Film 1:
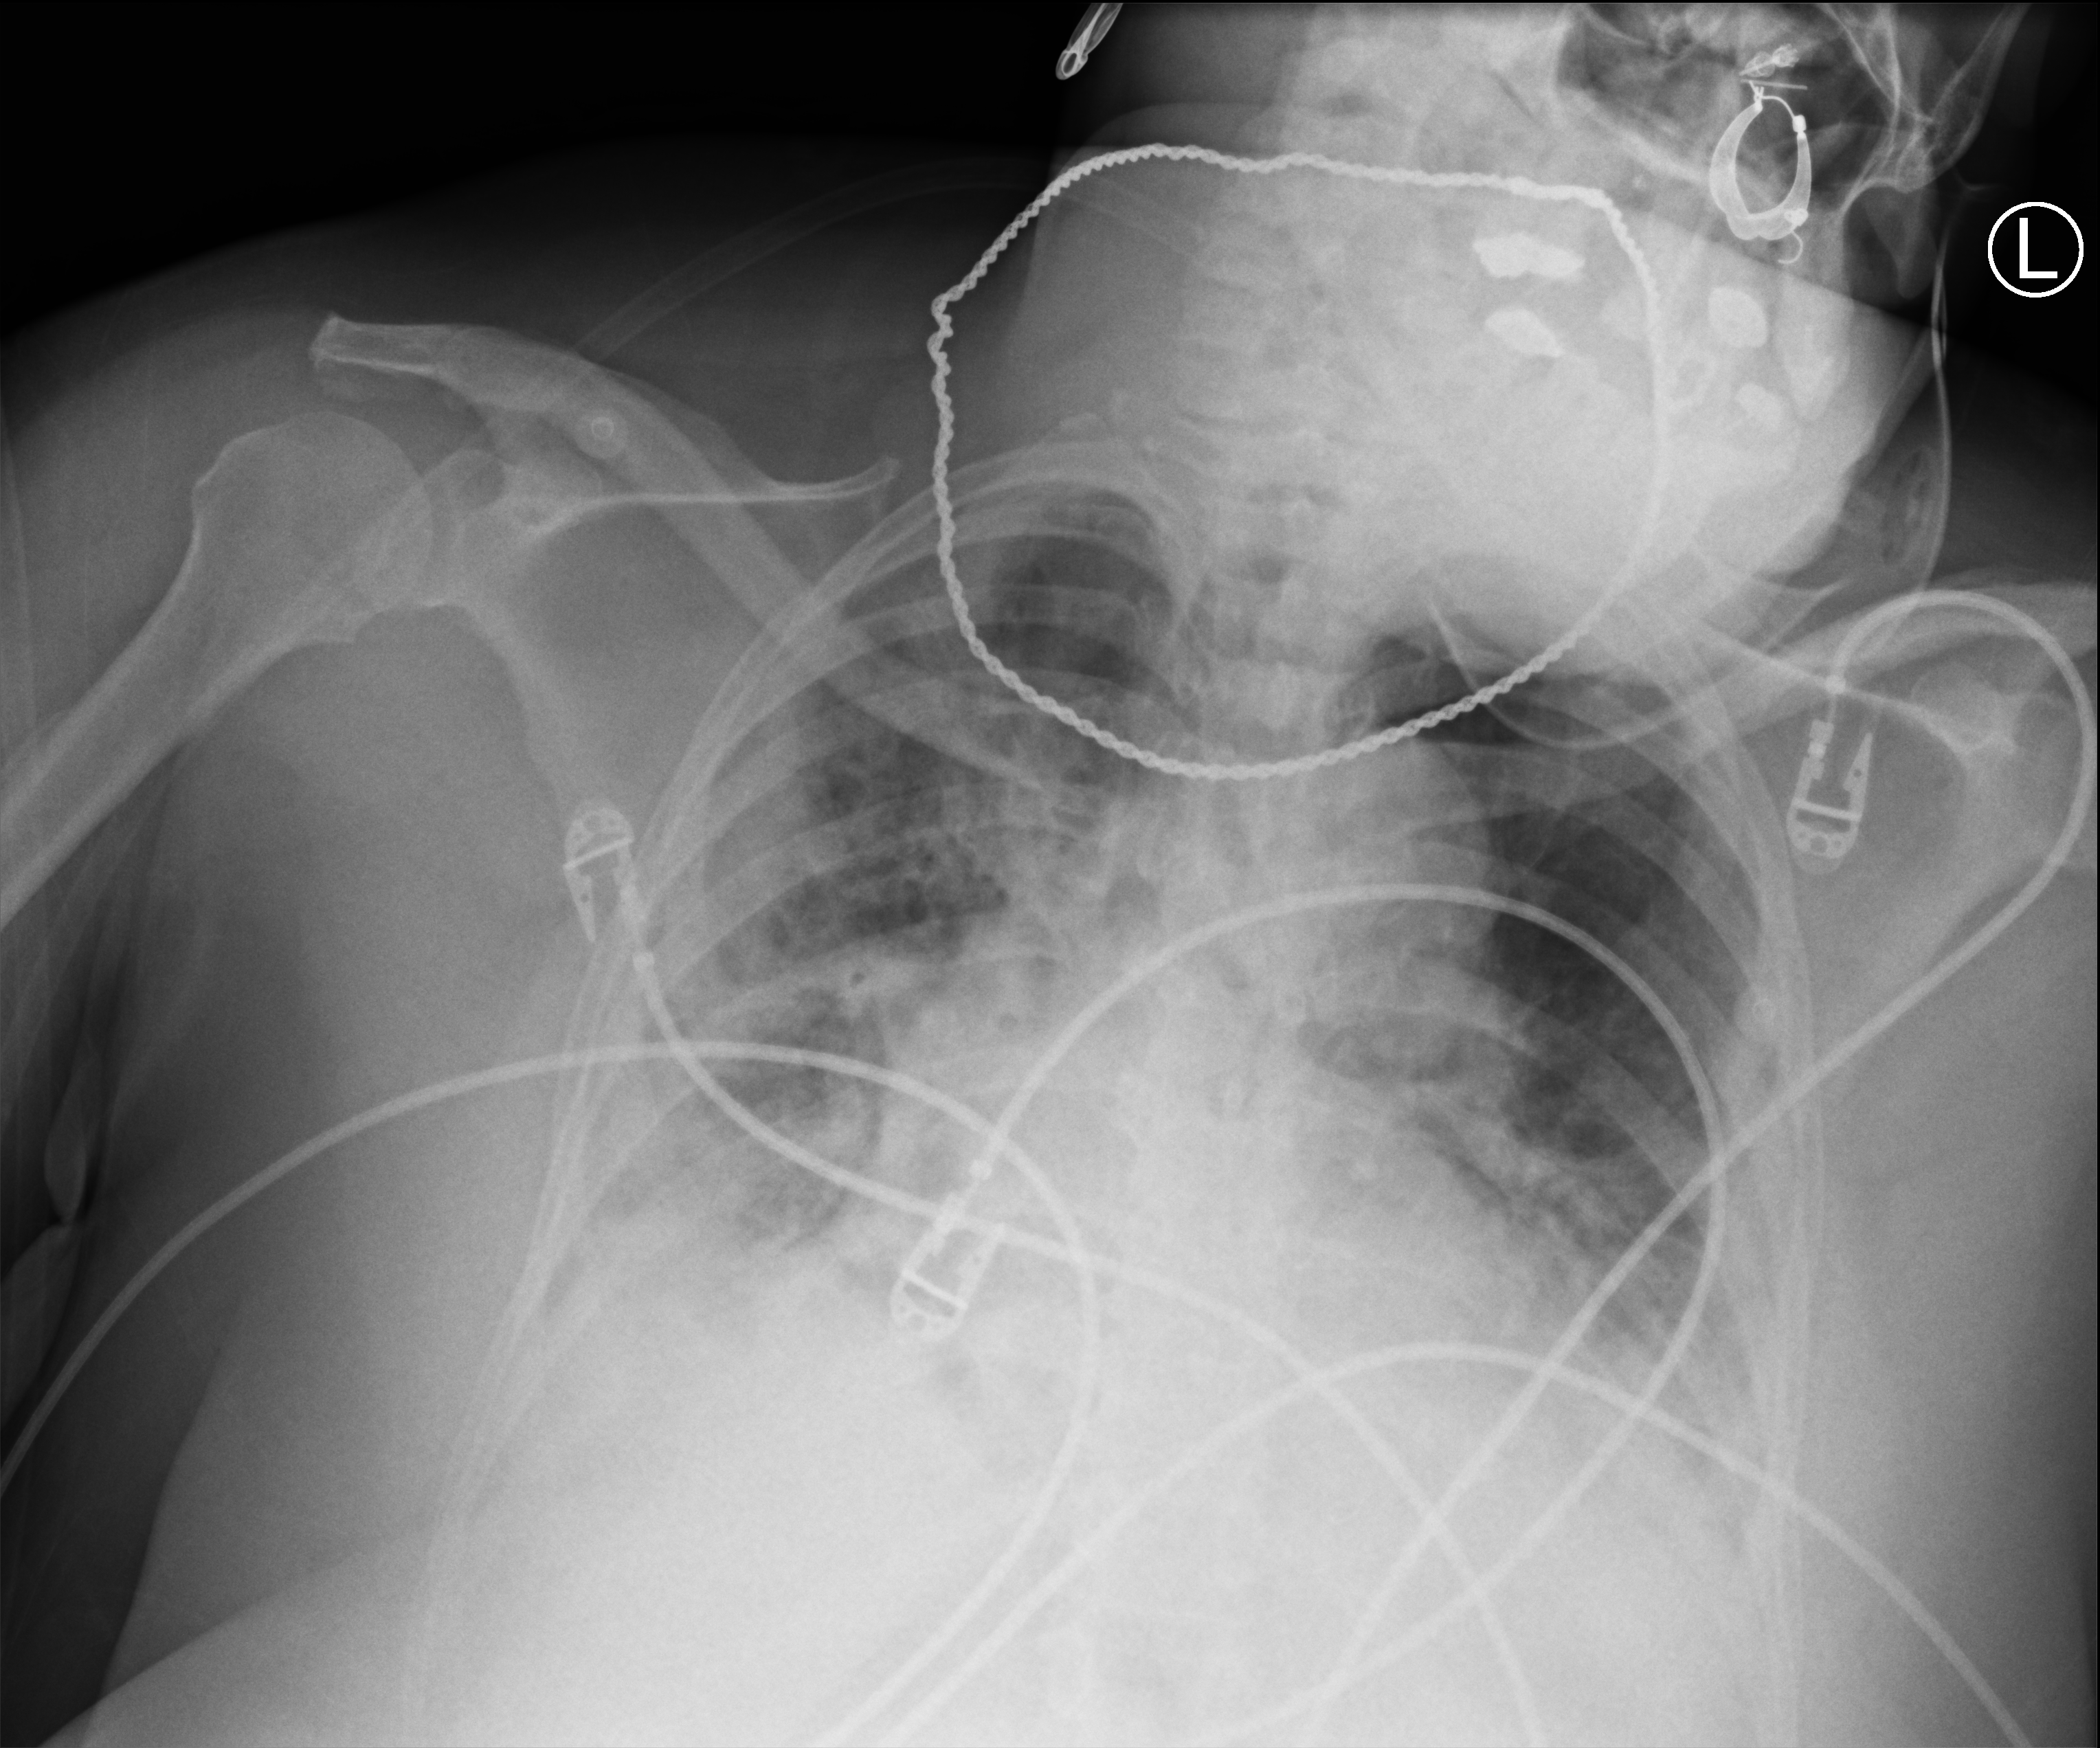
Frontal chest film.
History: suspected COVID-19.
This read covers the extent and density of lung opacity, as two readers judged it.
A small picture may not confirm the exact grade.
Right lung: mixed opacity, mostly consolidation, involving 51–75%. Left lung: mixed opacity, mostly consolidation, involving up to 50% (readers differ).
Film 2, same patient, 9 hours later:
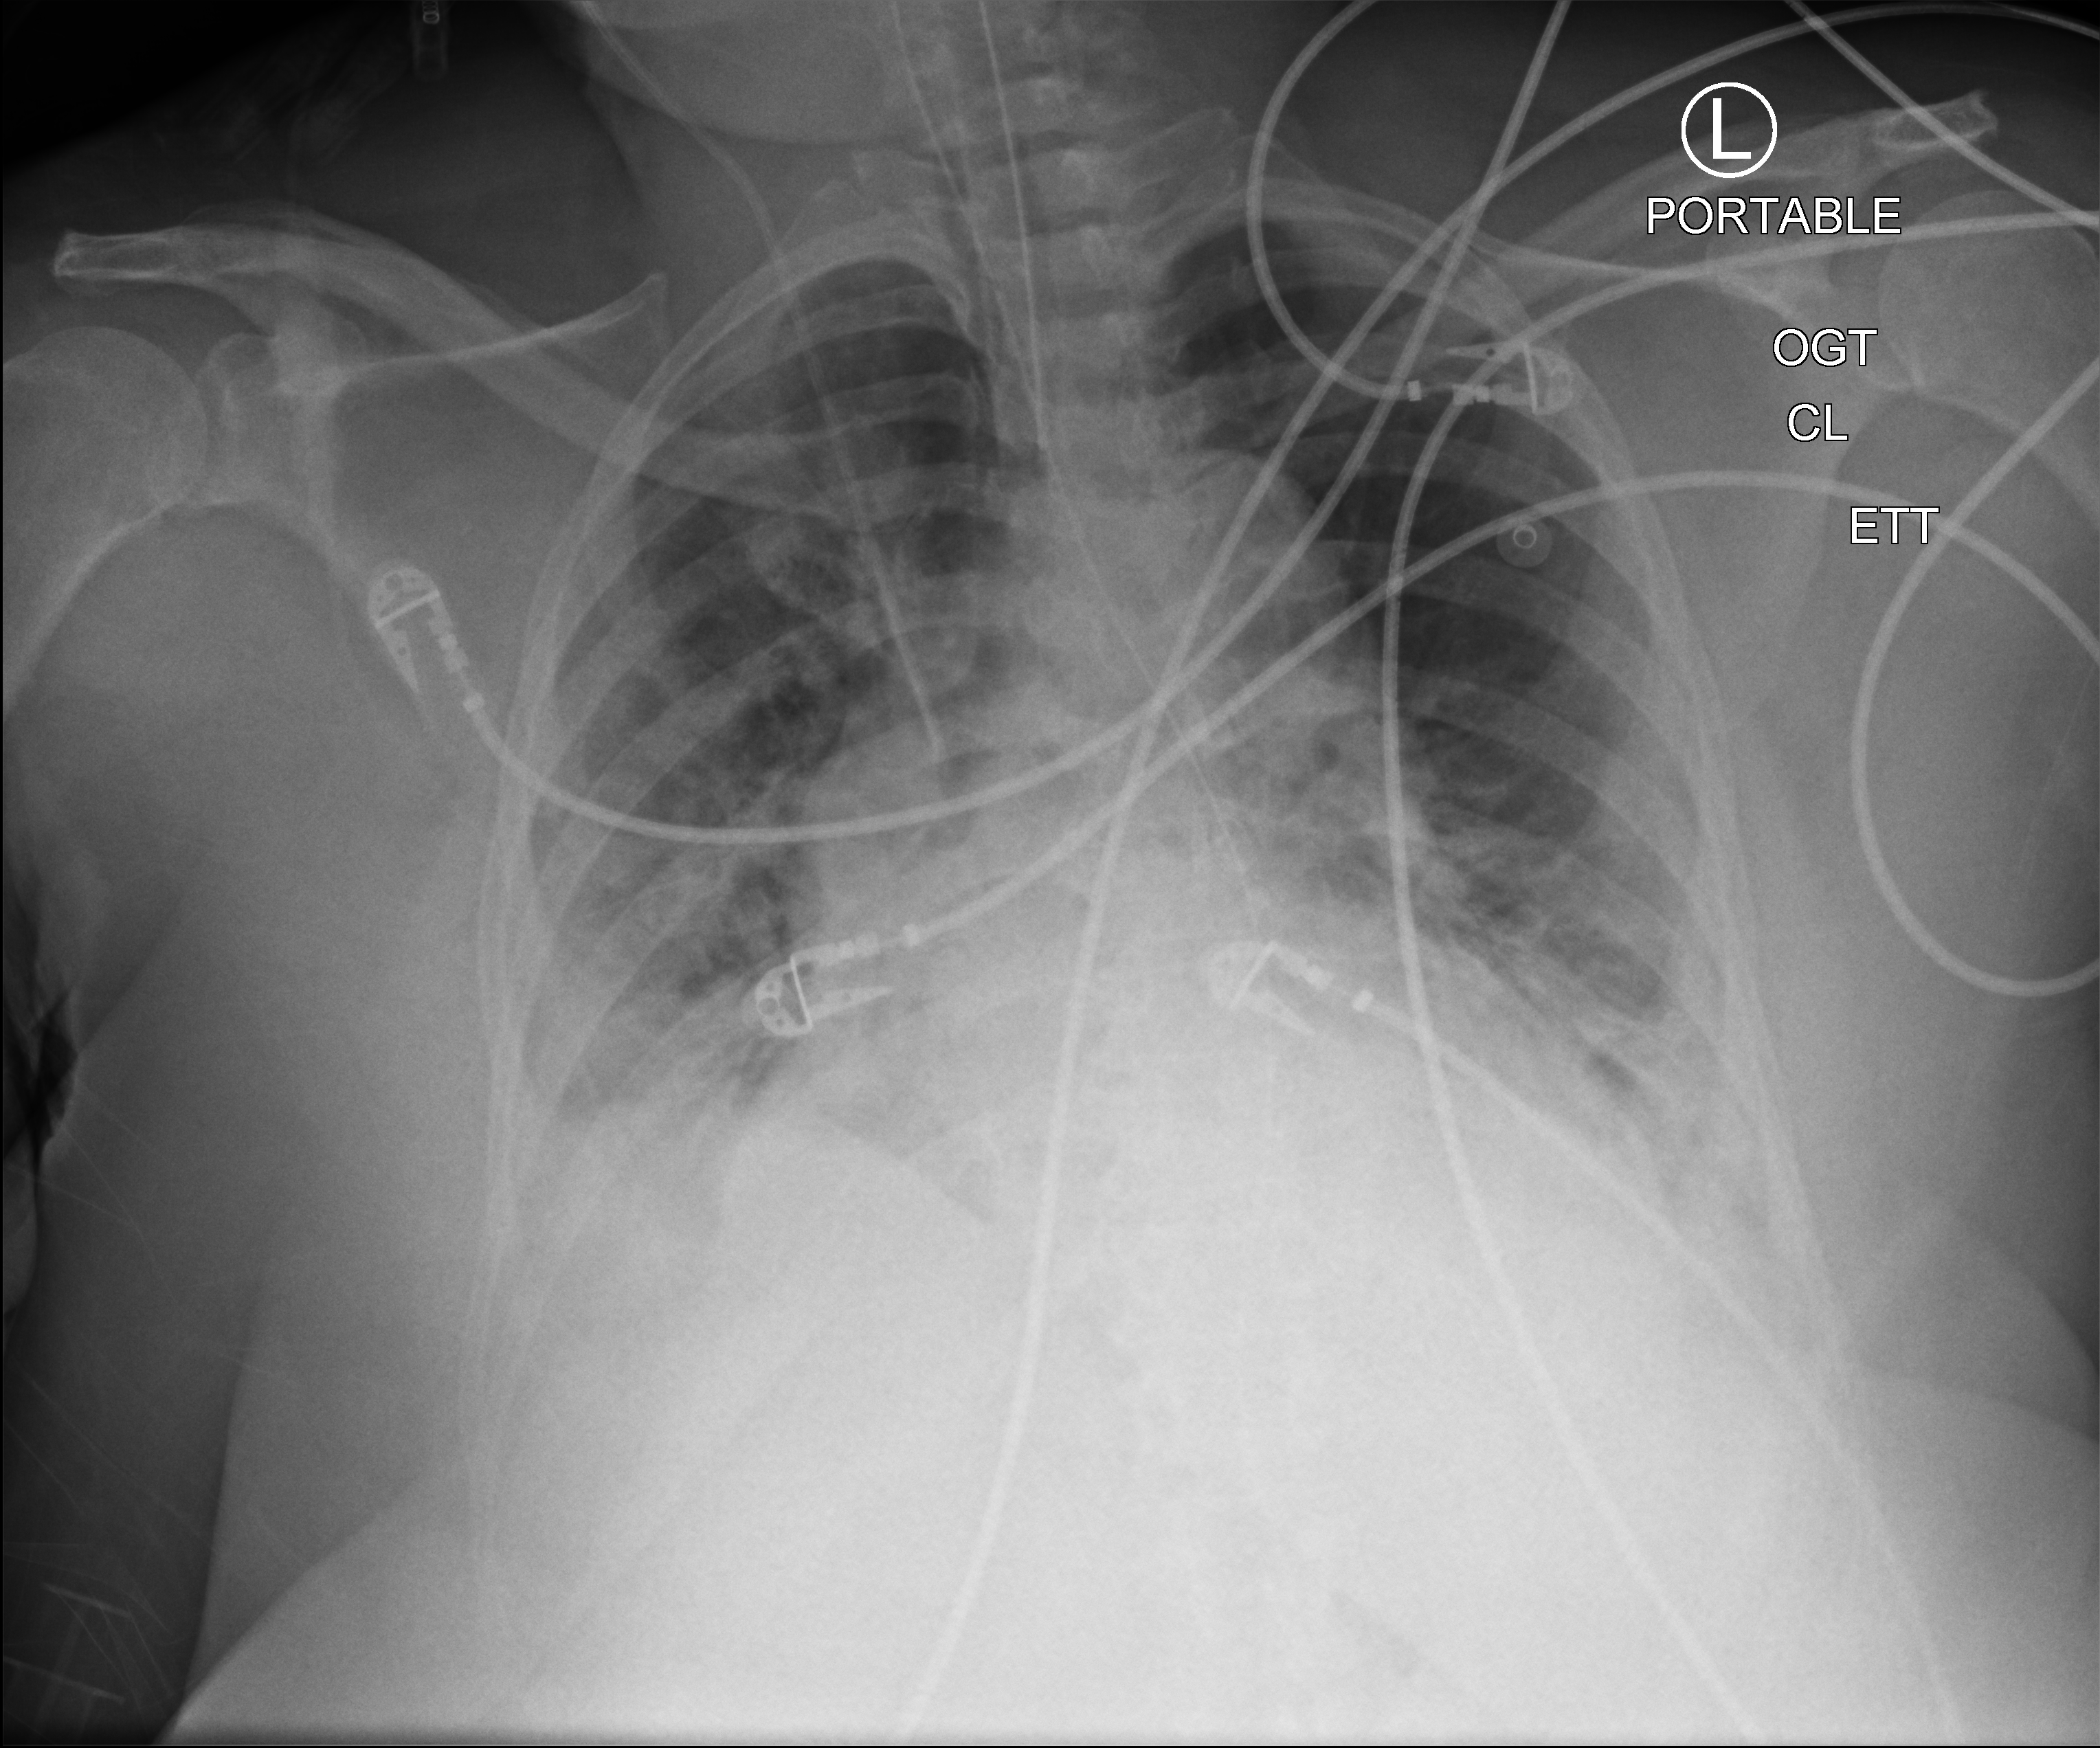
Right lung: one reader saw ground-glass opacity, involving 51–75%; the other saw mixed opacity, mostly ground-glass, involving 51–75%. Left lung: one reader saw mixed opacity, mostly ground-glass, involving 25–50%; the other saw mixed opacity, mostly consolidation, involving 25–50%.
Mean total extent rose from 4.5 of 8 on the first film to 5 on the last.